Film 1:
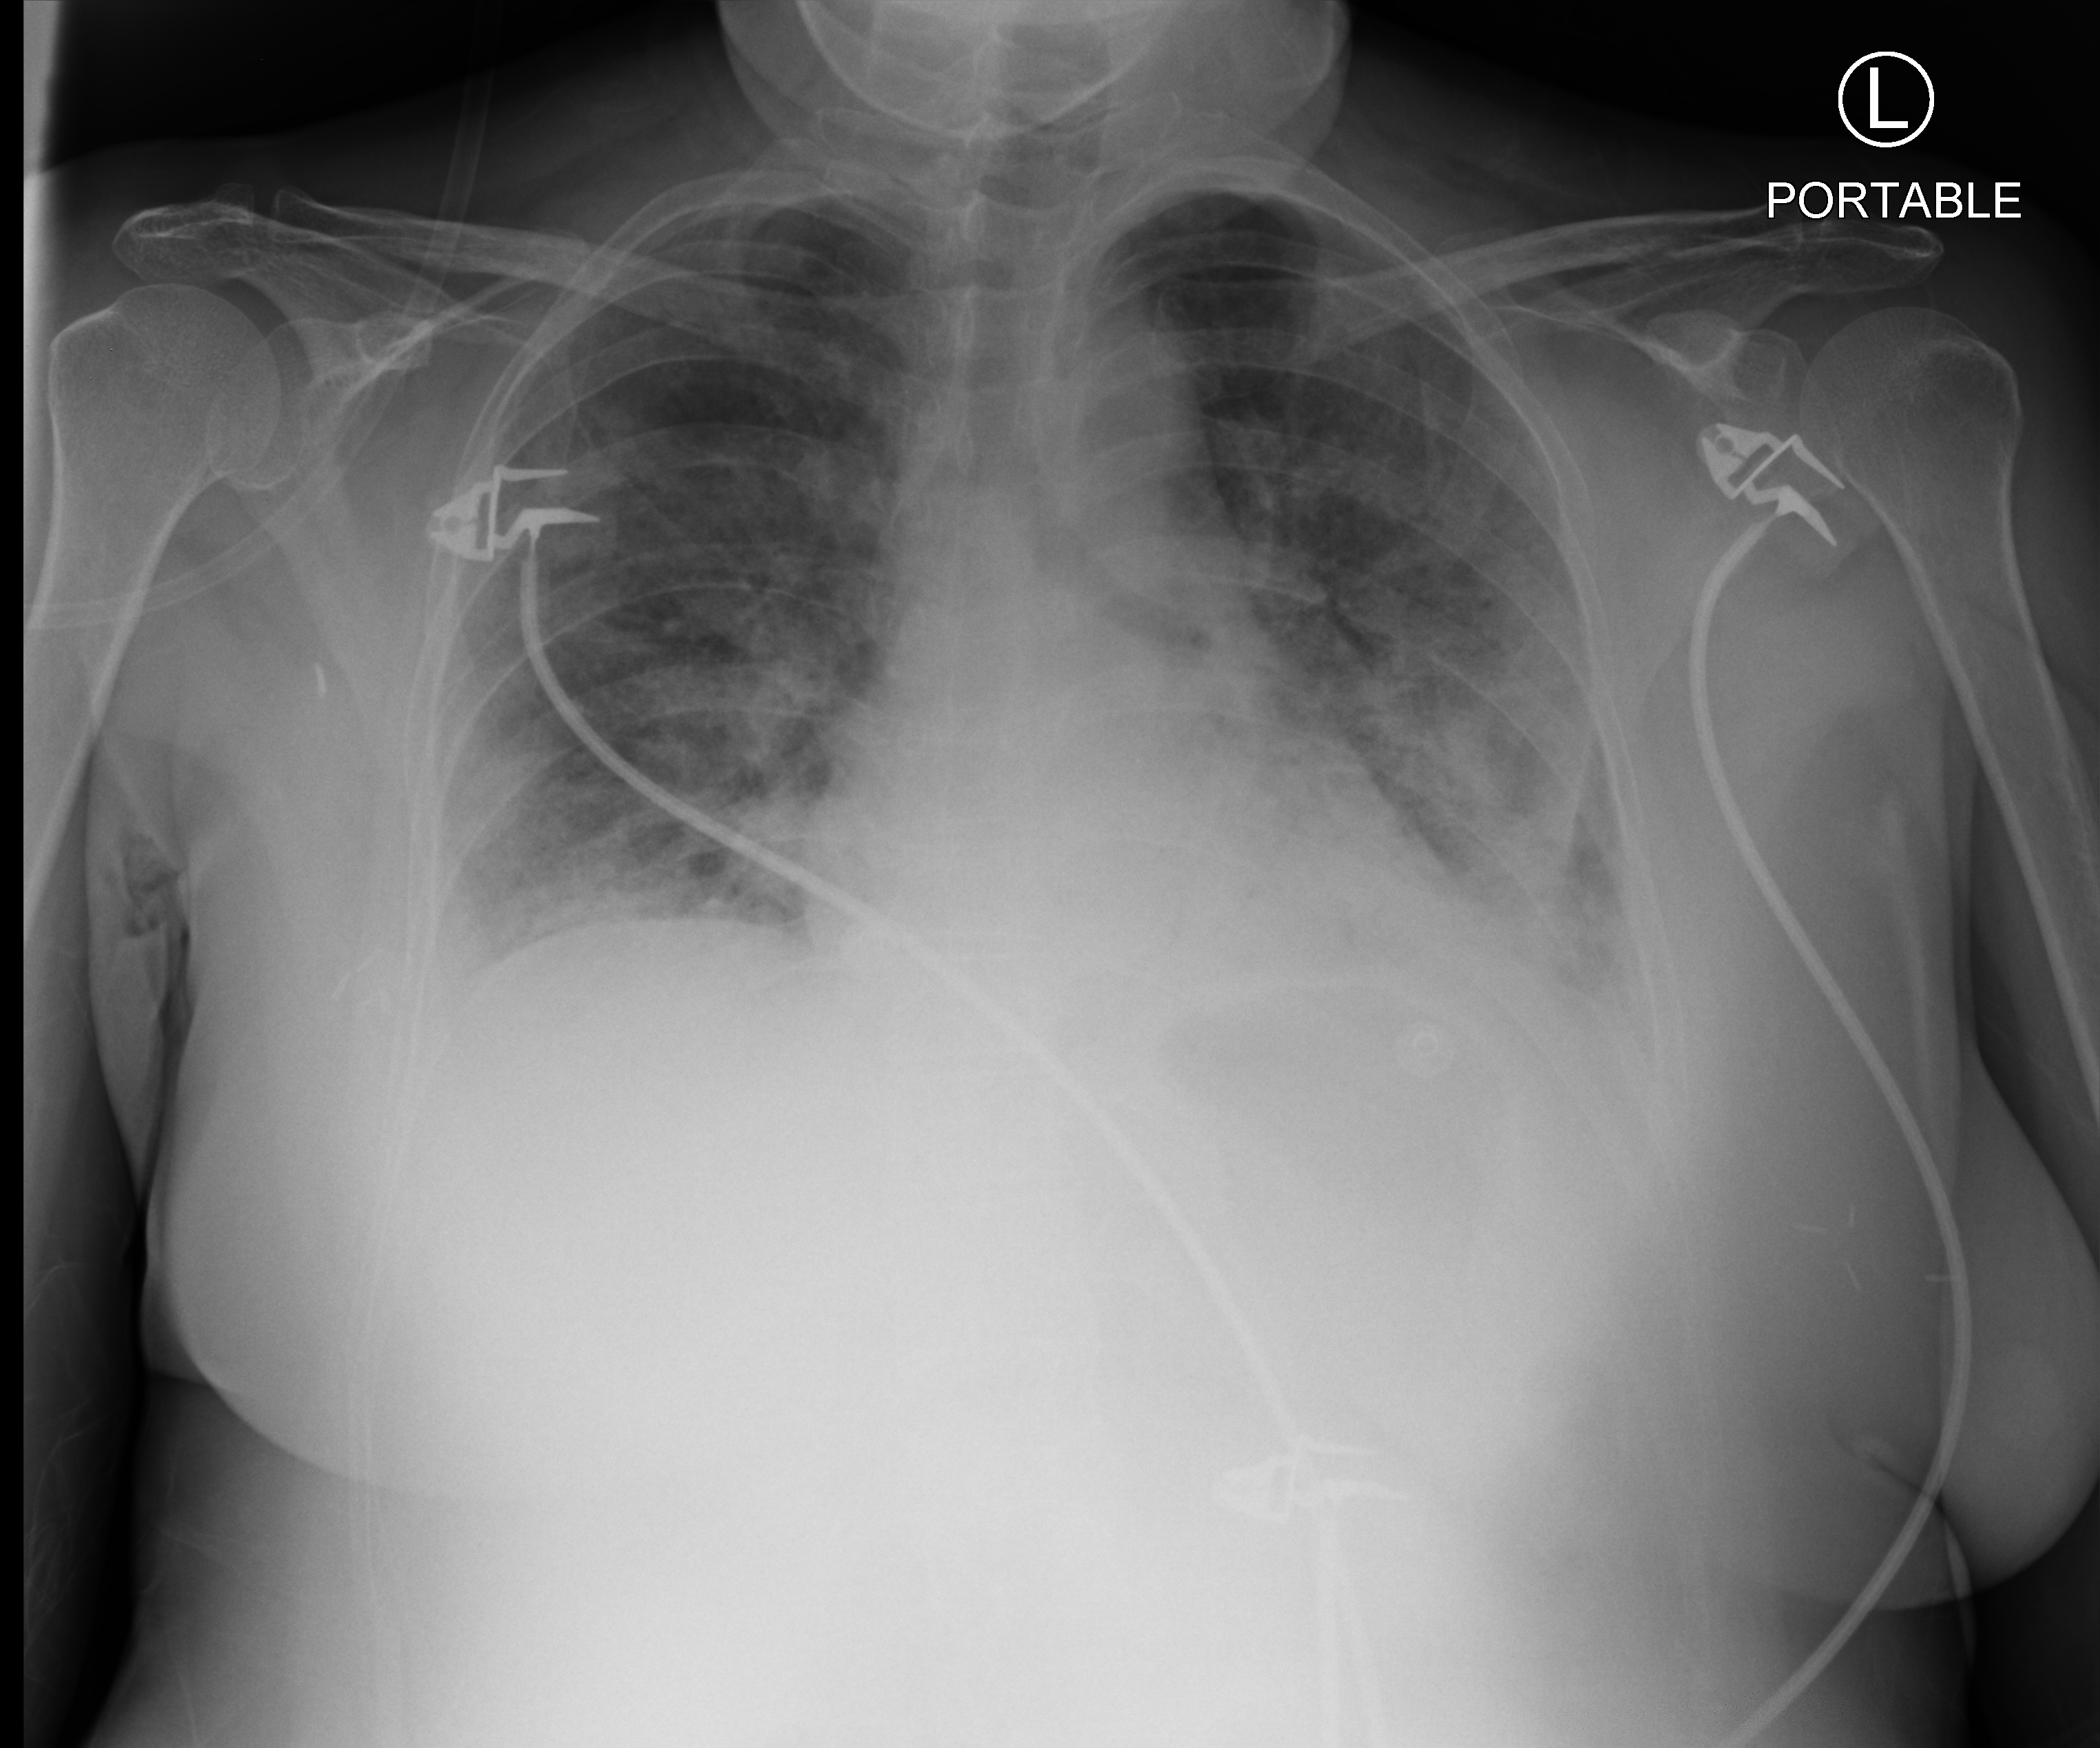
Frontal chest film.
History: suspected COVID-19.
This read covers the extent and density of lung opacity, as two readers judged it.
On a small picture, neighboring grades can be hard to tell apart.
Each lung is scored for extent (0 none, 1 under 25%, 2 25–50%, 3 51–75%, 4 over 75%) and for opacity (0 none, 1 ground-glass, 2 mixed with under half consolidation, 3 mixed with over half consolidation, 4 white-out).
Reader 1: extent right 3, left 3 (total 6); opacity right 1, left 1 (total 2).
Reader 2: extent right 3, left 3 (total 6); opacity right 2, left 2 (total 4).
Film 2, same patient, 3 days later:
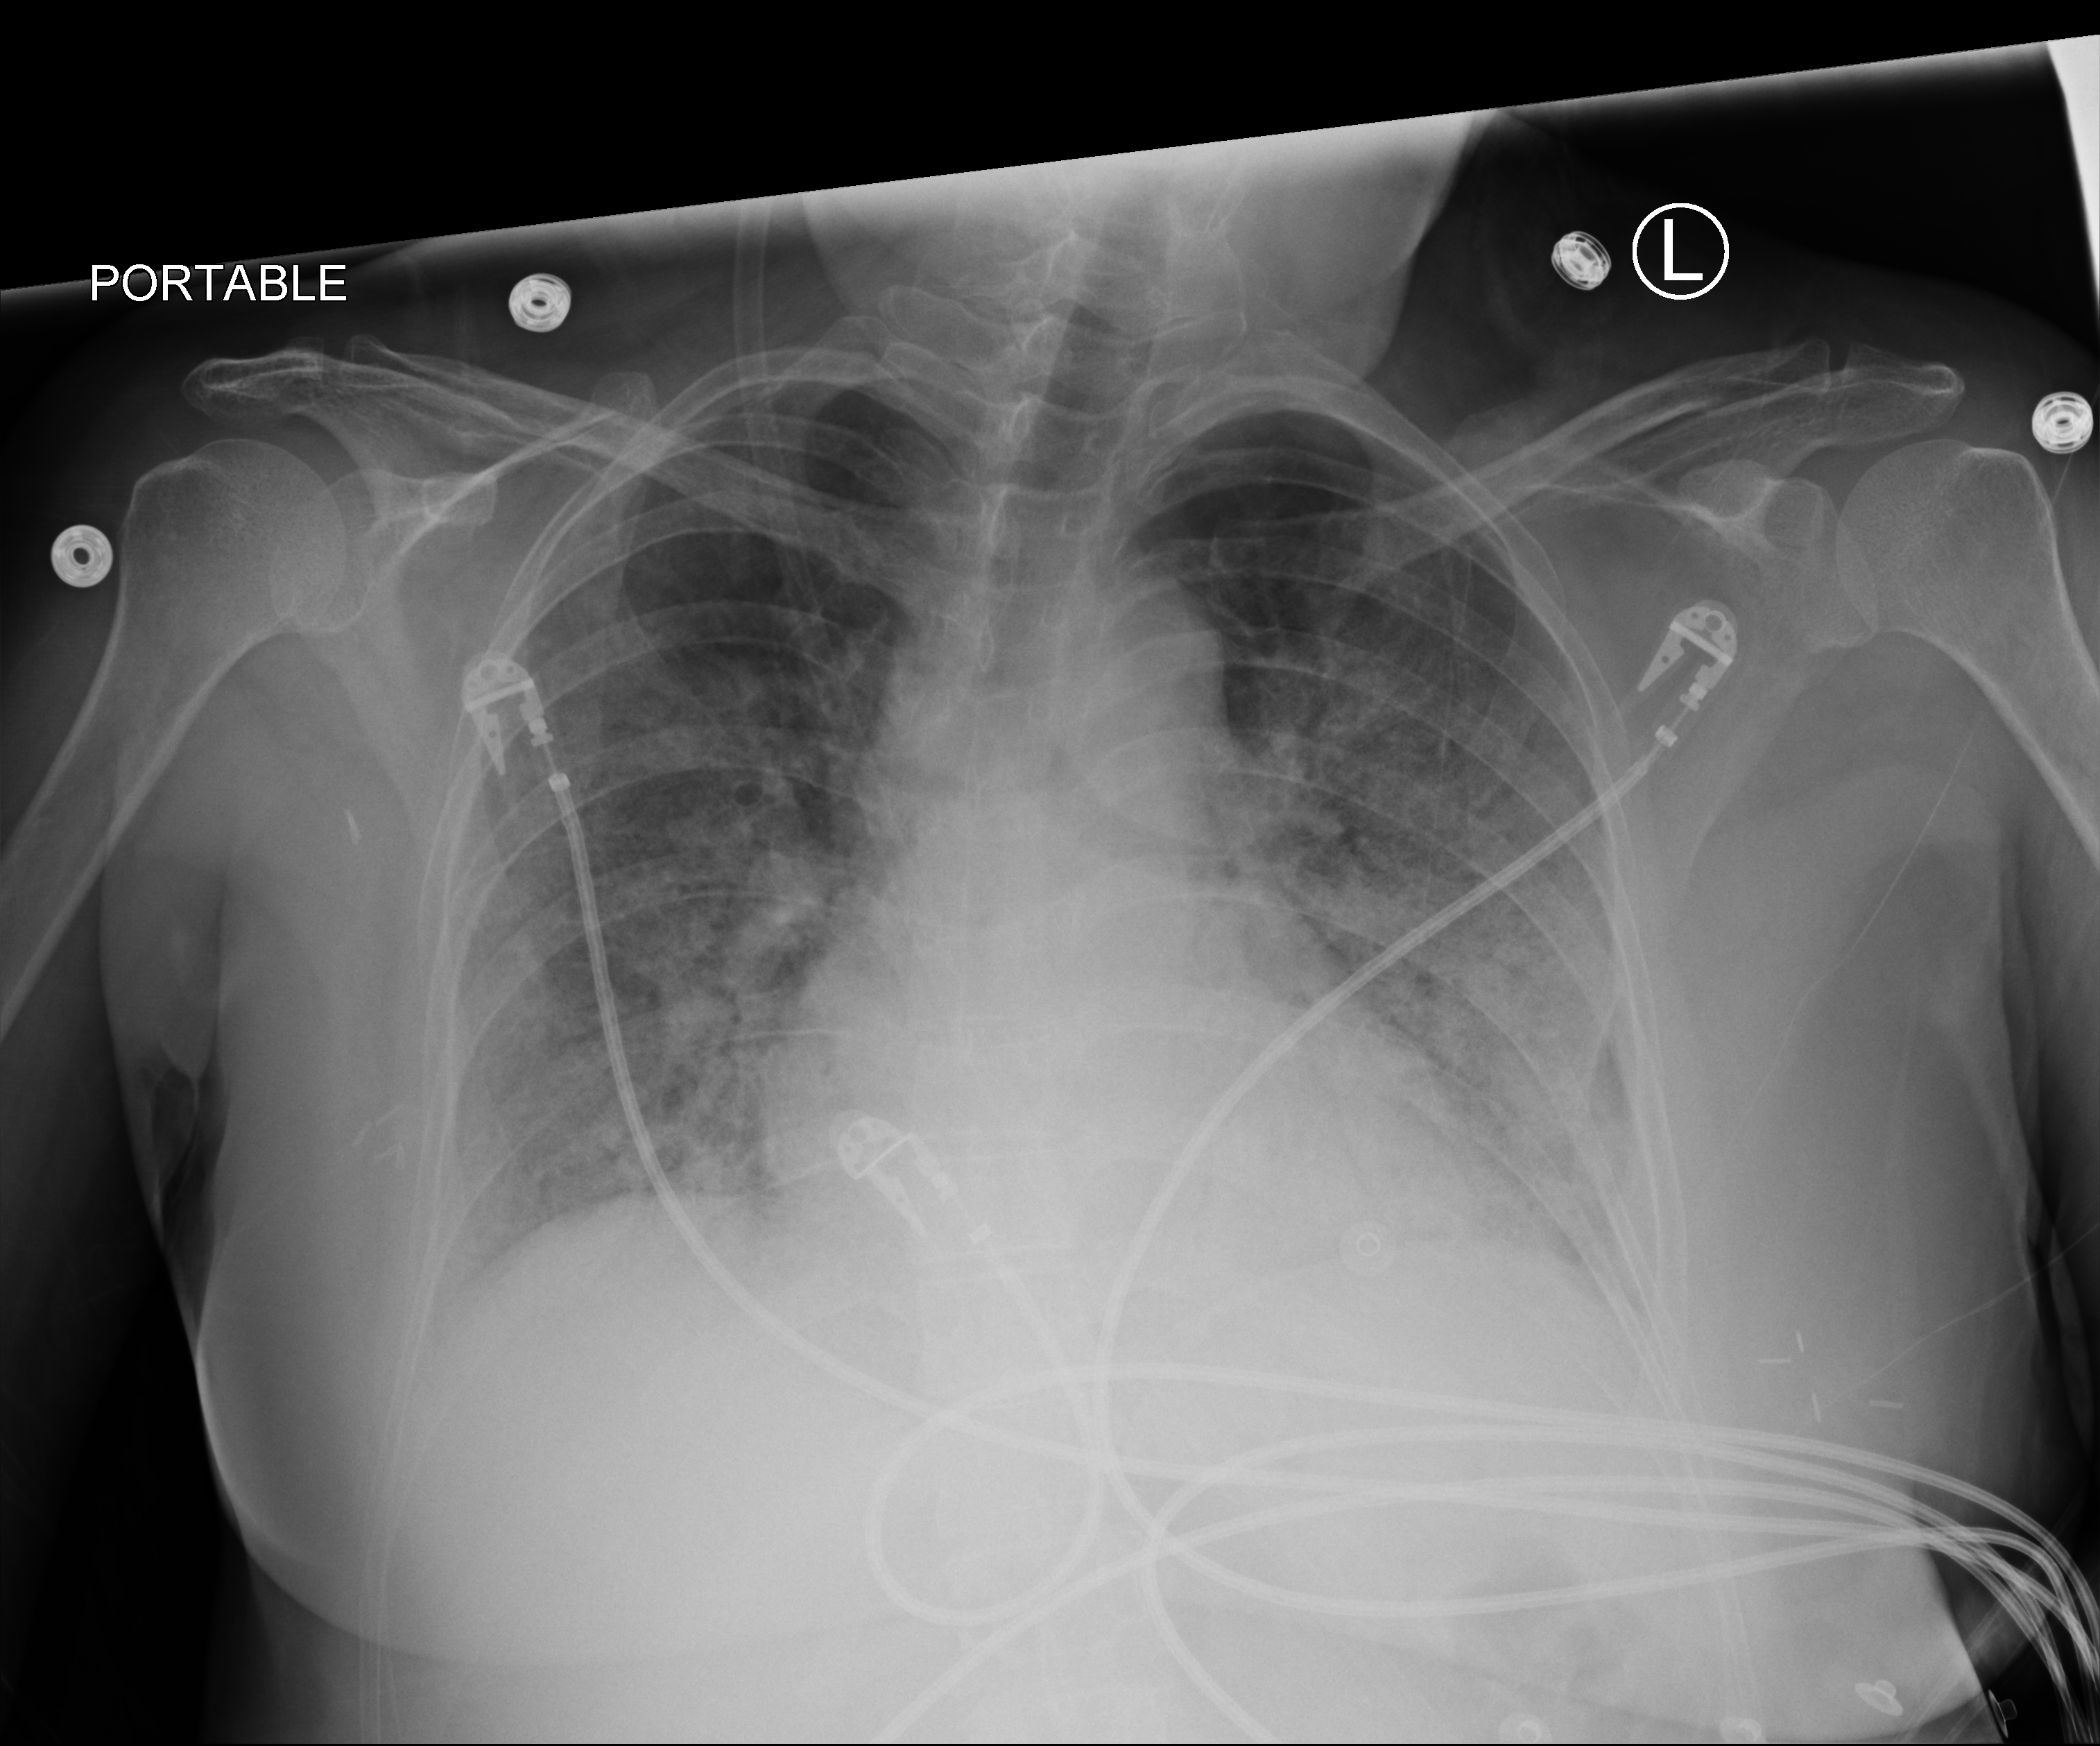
Reader 1: extent right 4, left 4 (total 8); opacity right 1, left 1 (total 2).
Reader 2: extent right 3, left 3 (total 6); opacity right 2, left 2 (total 4).
From the first film to the last, mean total extent rose from 6 to 7 of 8.